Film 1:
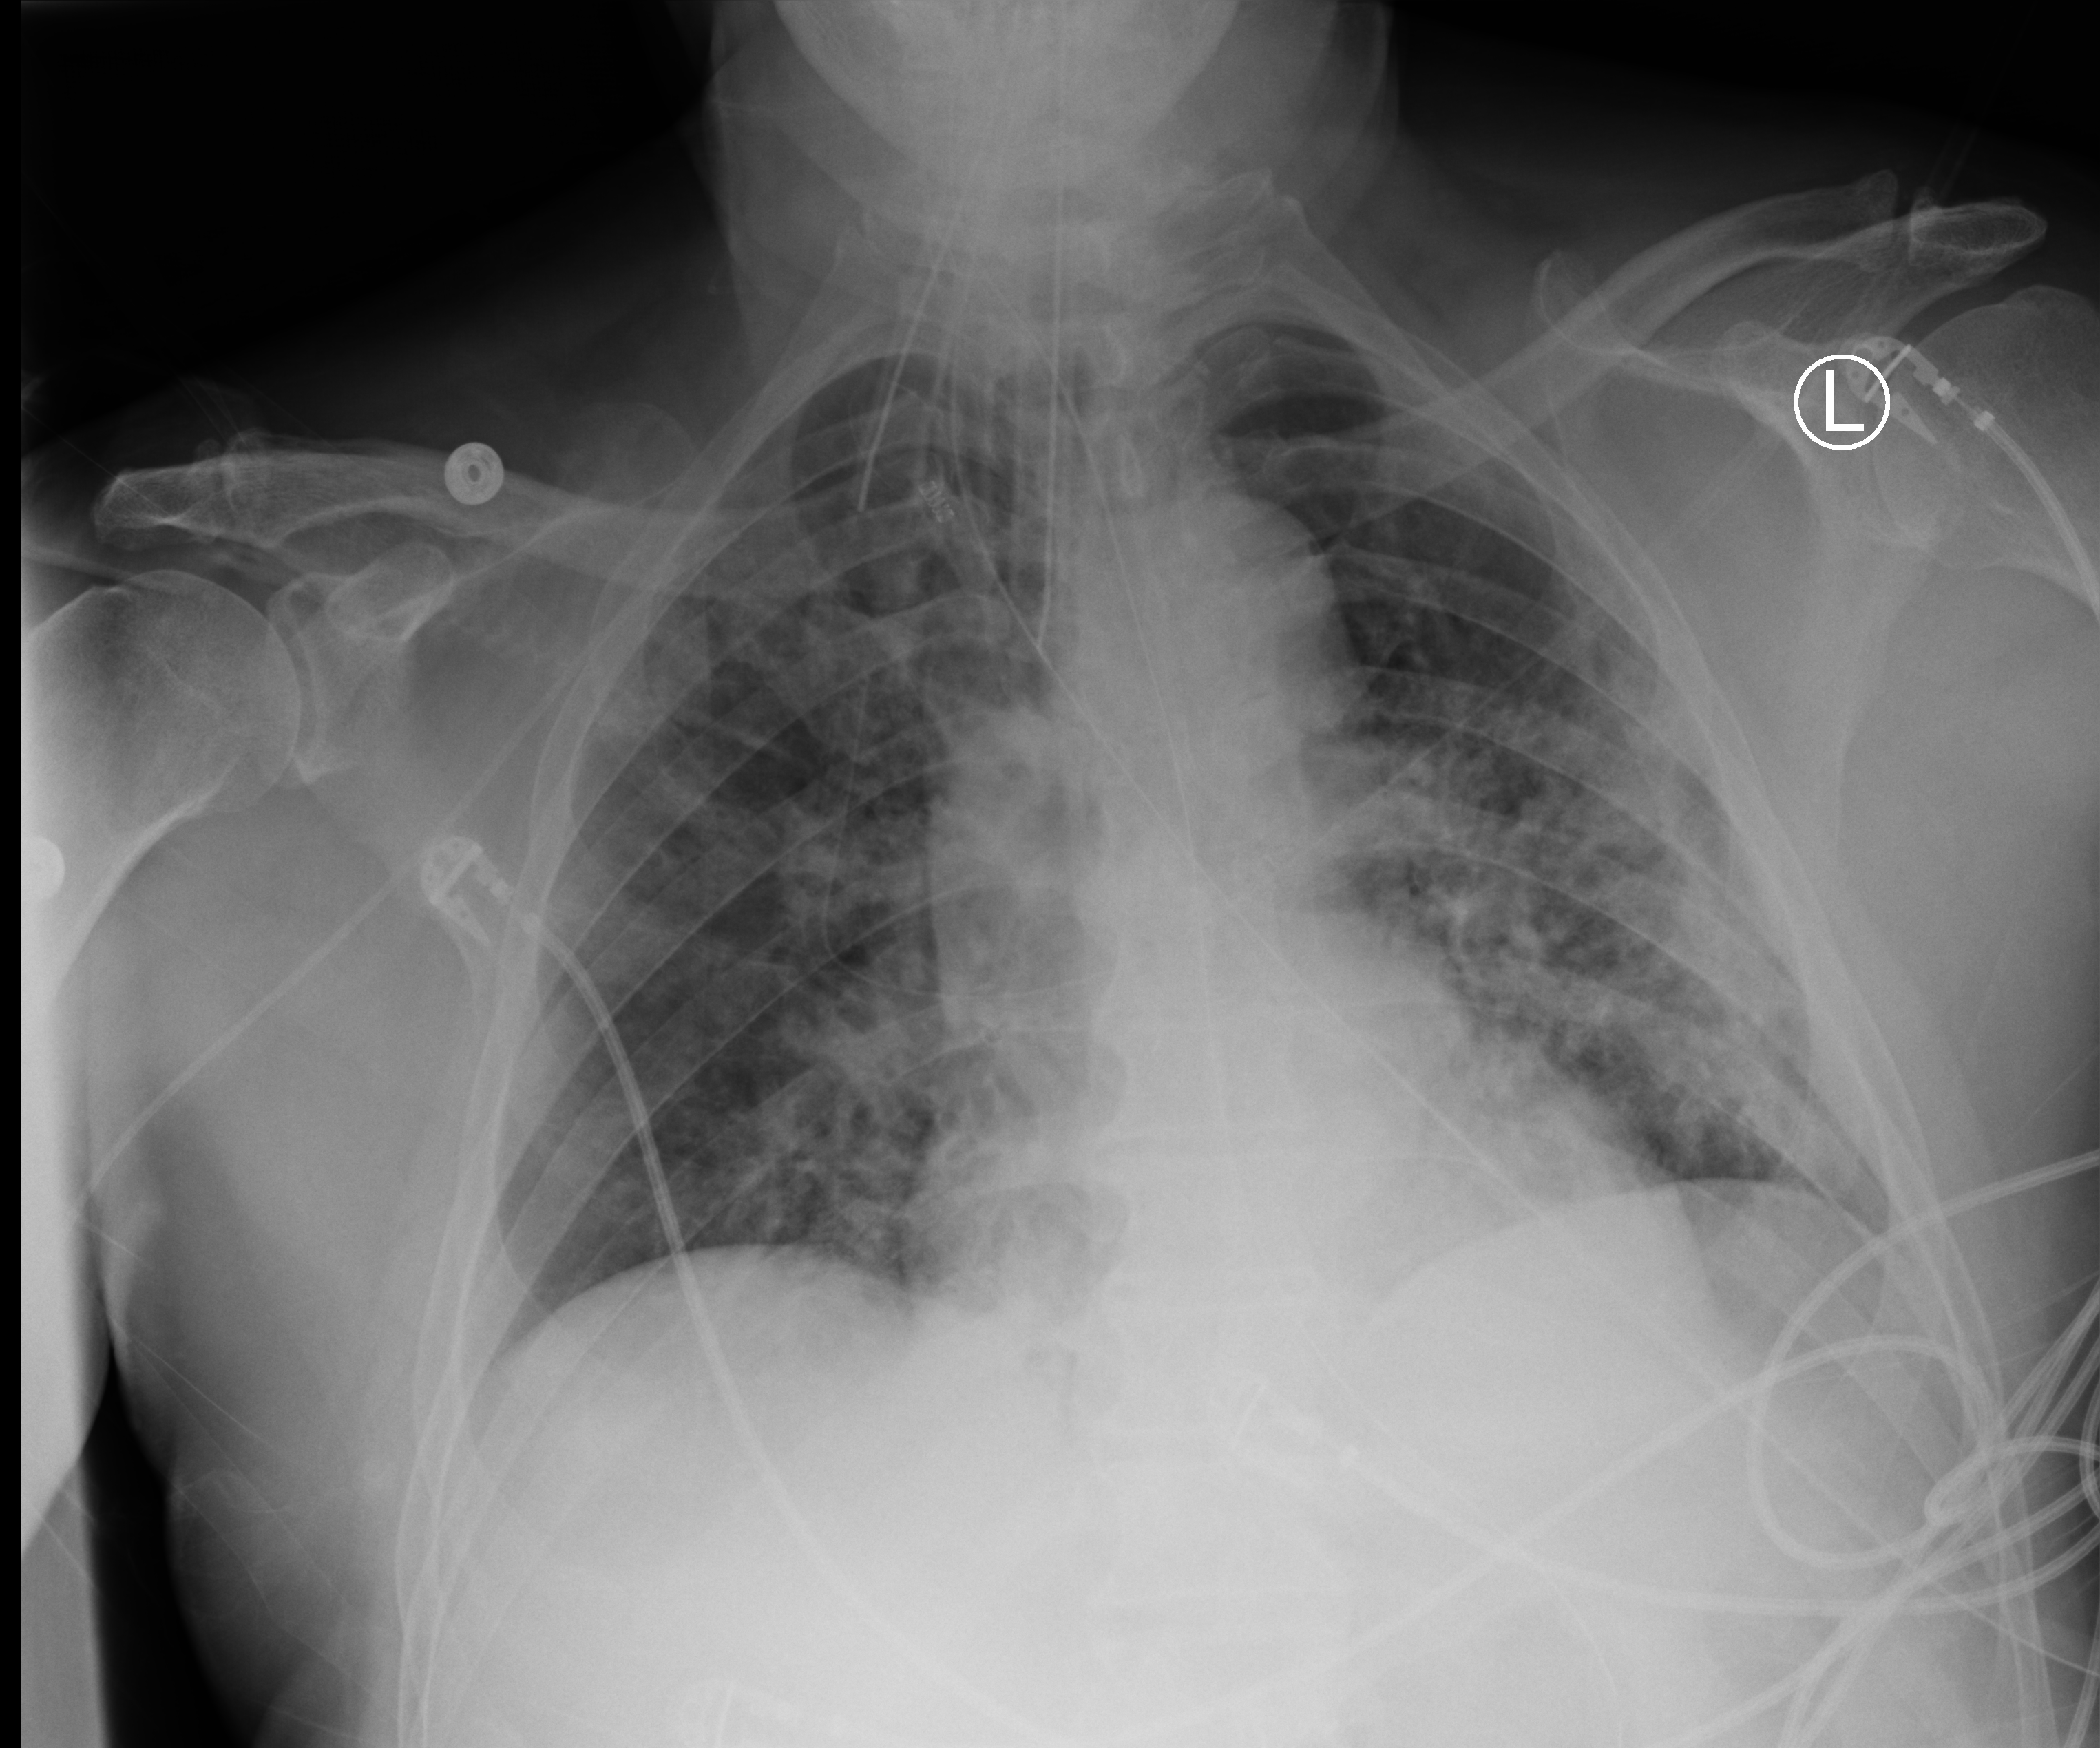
Frontal chest radiograph.
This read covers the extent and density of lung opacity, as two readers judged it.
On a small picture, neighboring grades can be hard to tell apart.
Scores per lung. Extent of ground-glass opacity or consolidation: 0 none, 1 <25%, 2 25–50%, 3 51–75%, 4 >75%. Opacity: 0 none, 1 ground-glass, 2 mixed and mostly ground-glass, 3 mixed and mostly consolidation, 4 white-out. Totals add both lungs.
Reader 1: extent right 3, left 3 (total 6); opacity right 2, left 3 (total 5).
Reader 2: extent right 3, left 3 (total 6); opacity right 3, left 3 (total 6).
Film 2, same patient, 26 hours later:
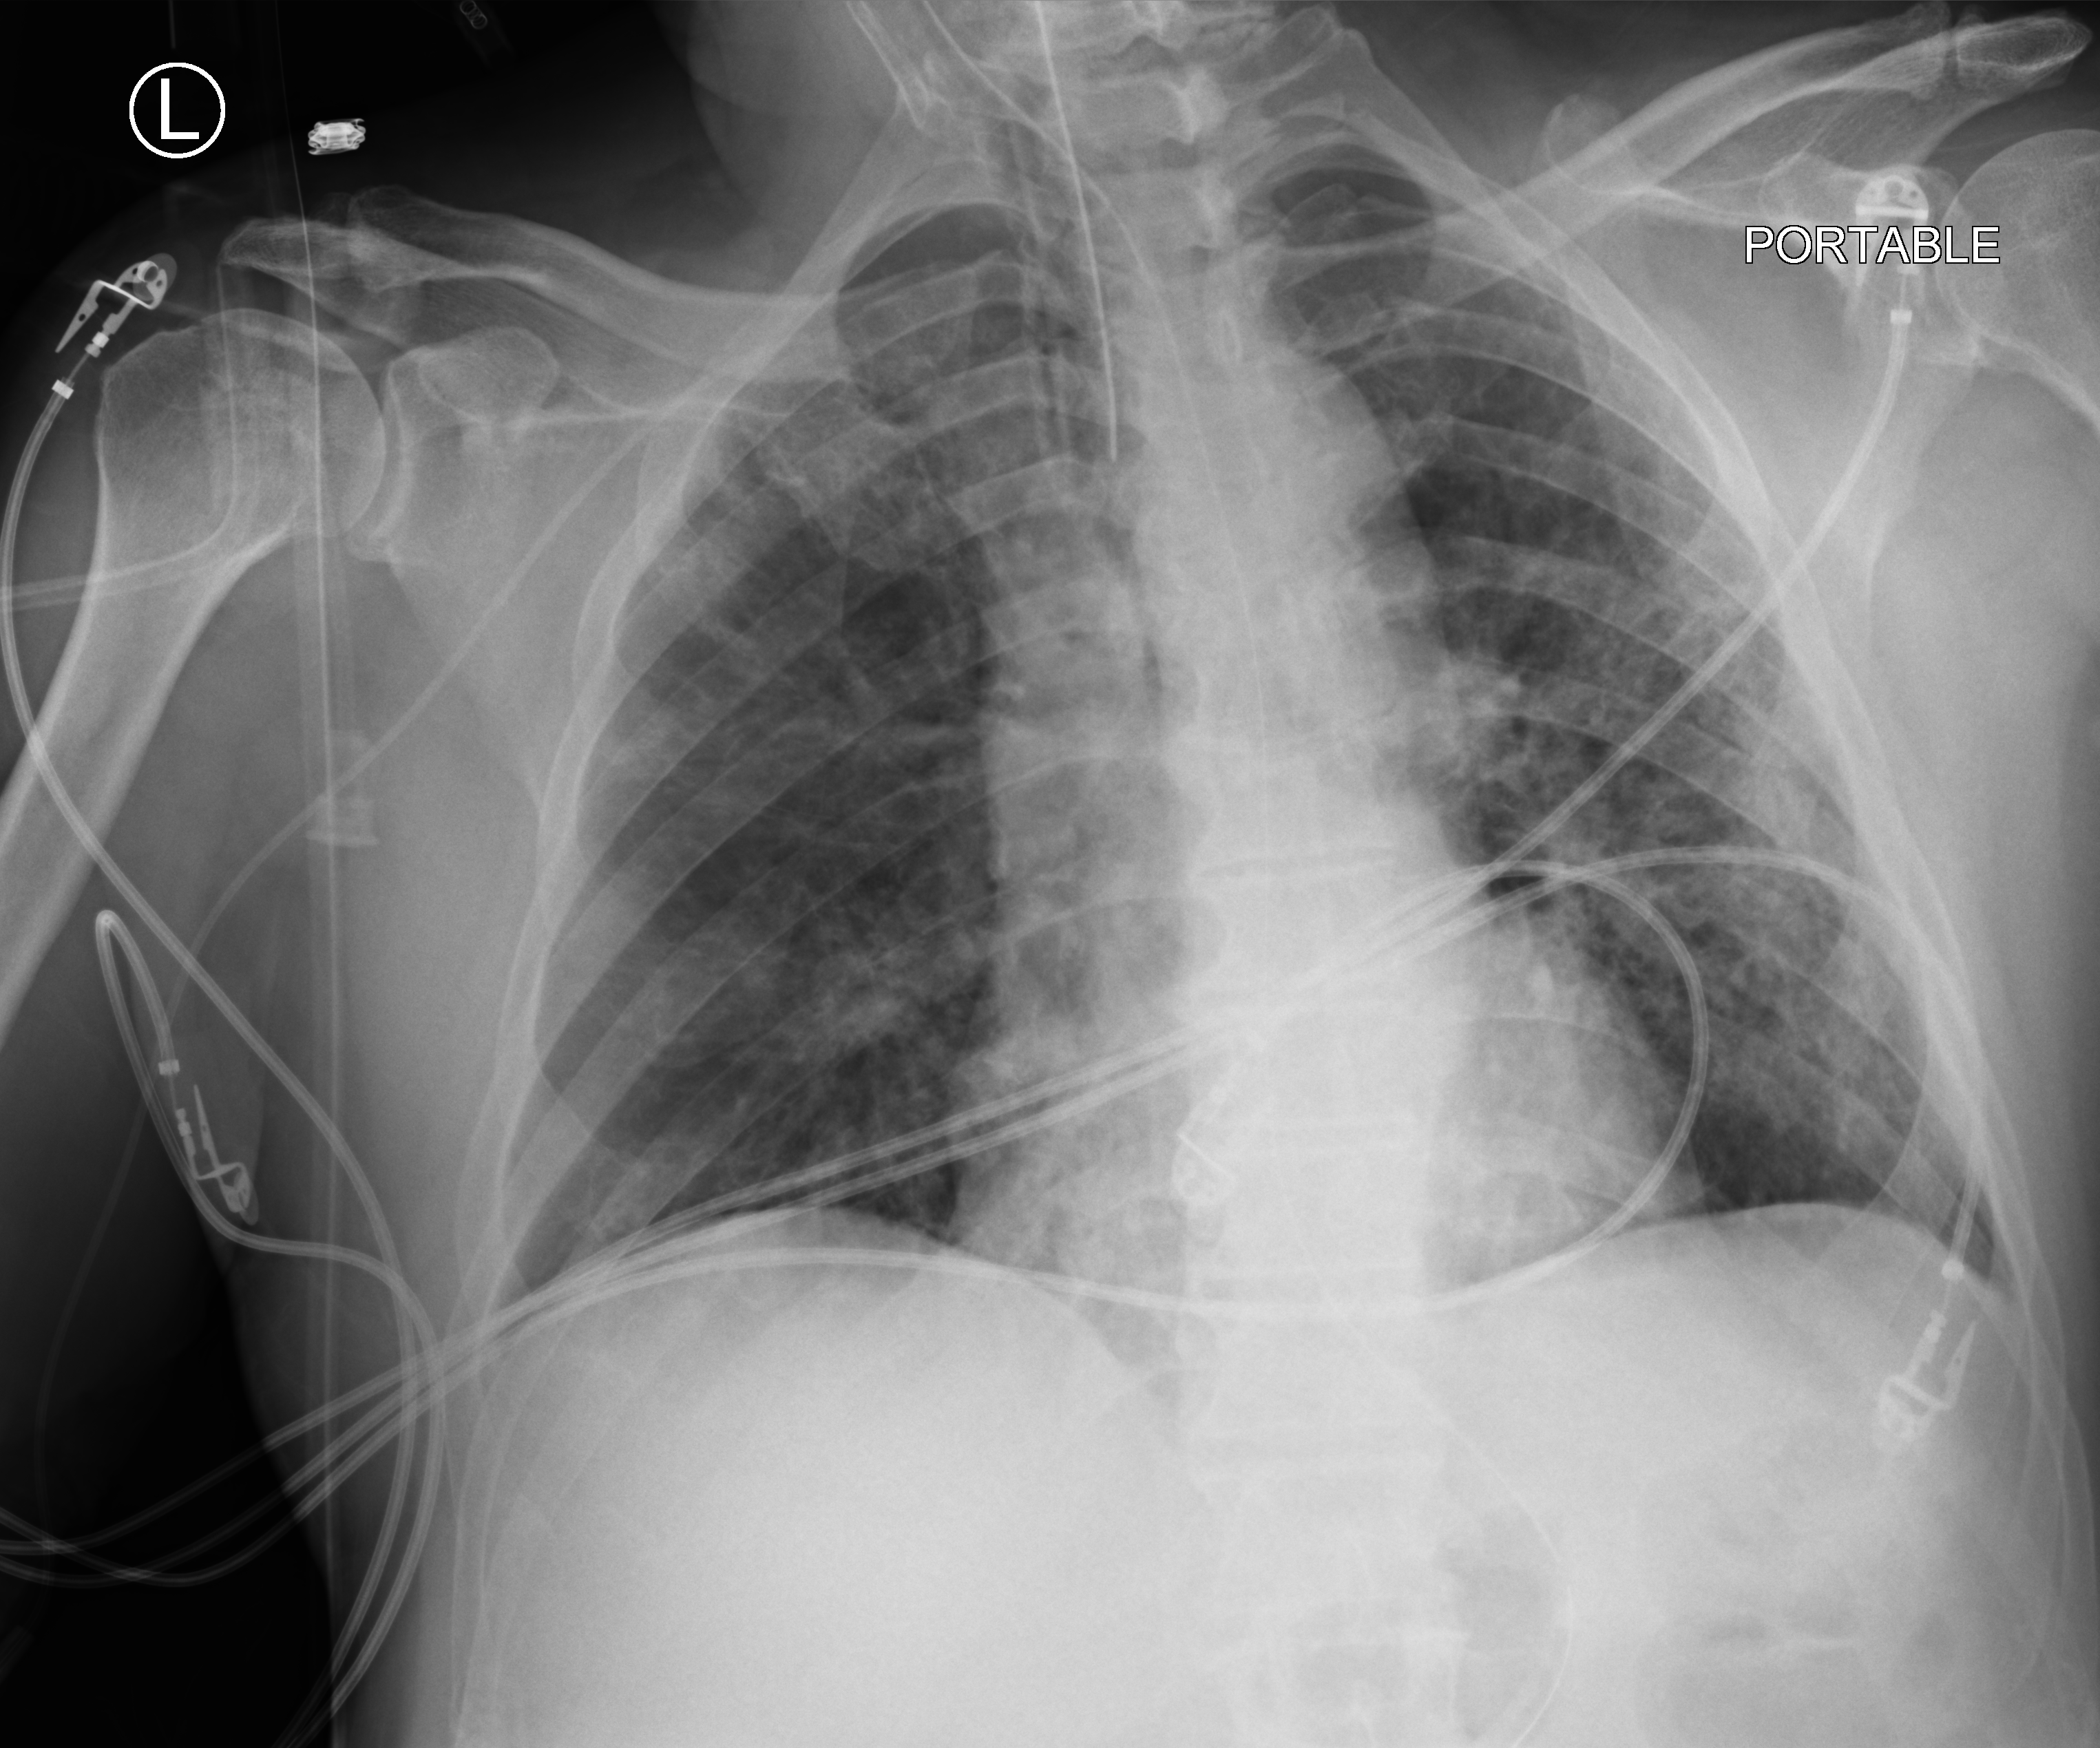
Reader 1: extent right 2, left 3 (total 5); opacity right 2, left 2 (total 4).
Reader 2: extent right 2, left 2 (total 4); opacity right 2, left 2 (total 4).
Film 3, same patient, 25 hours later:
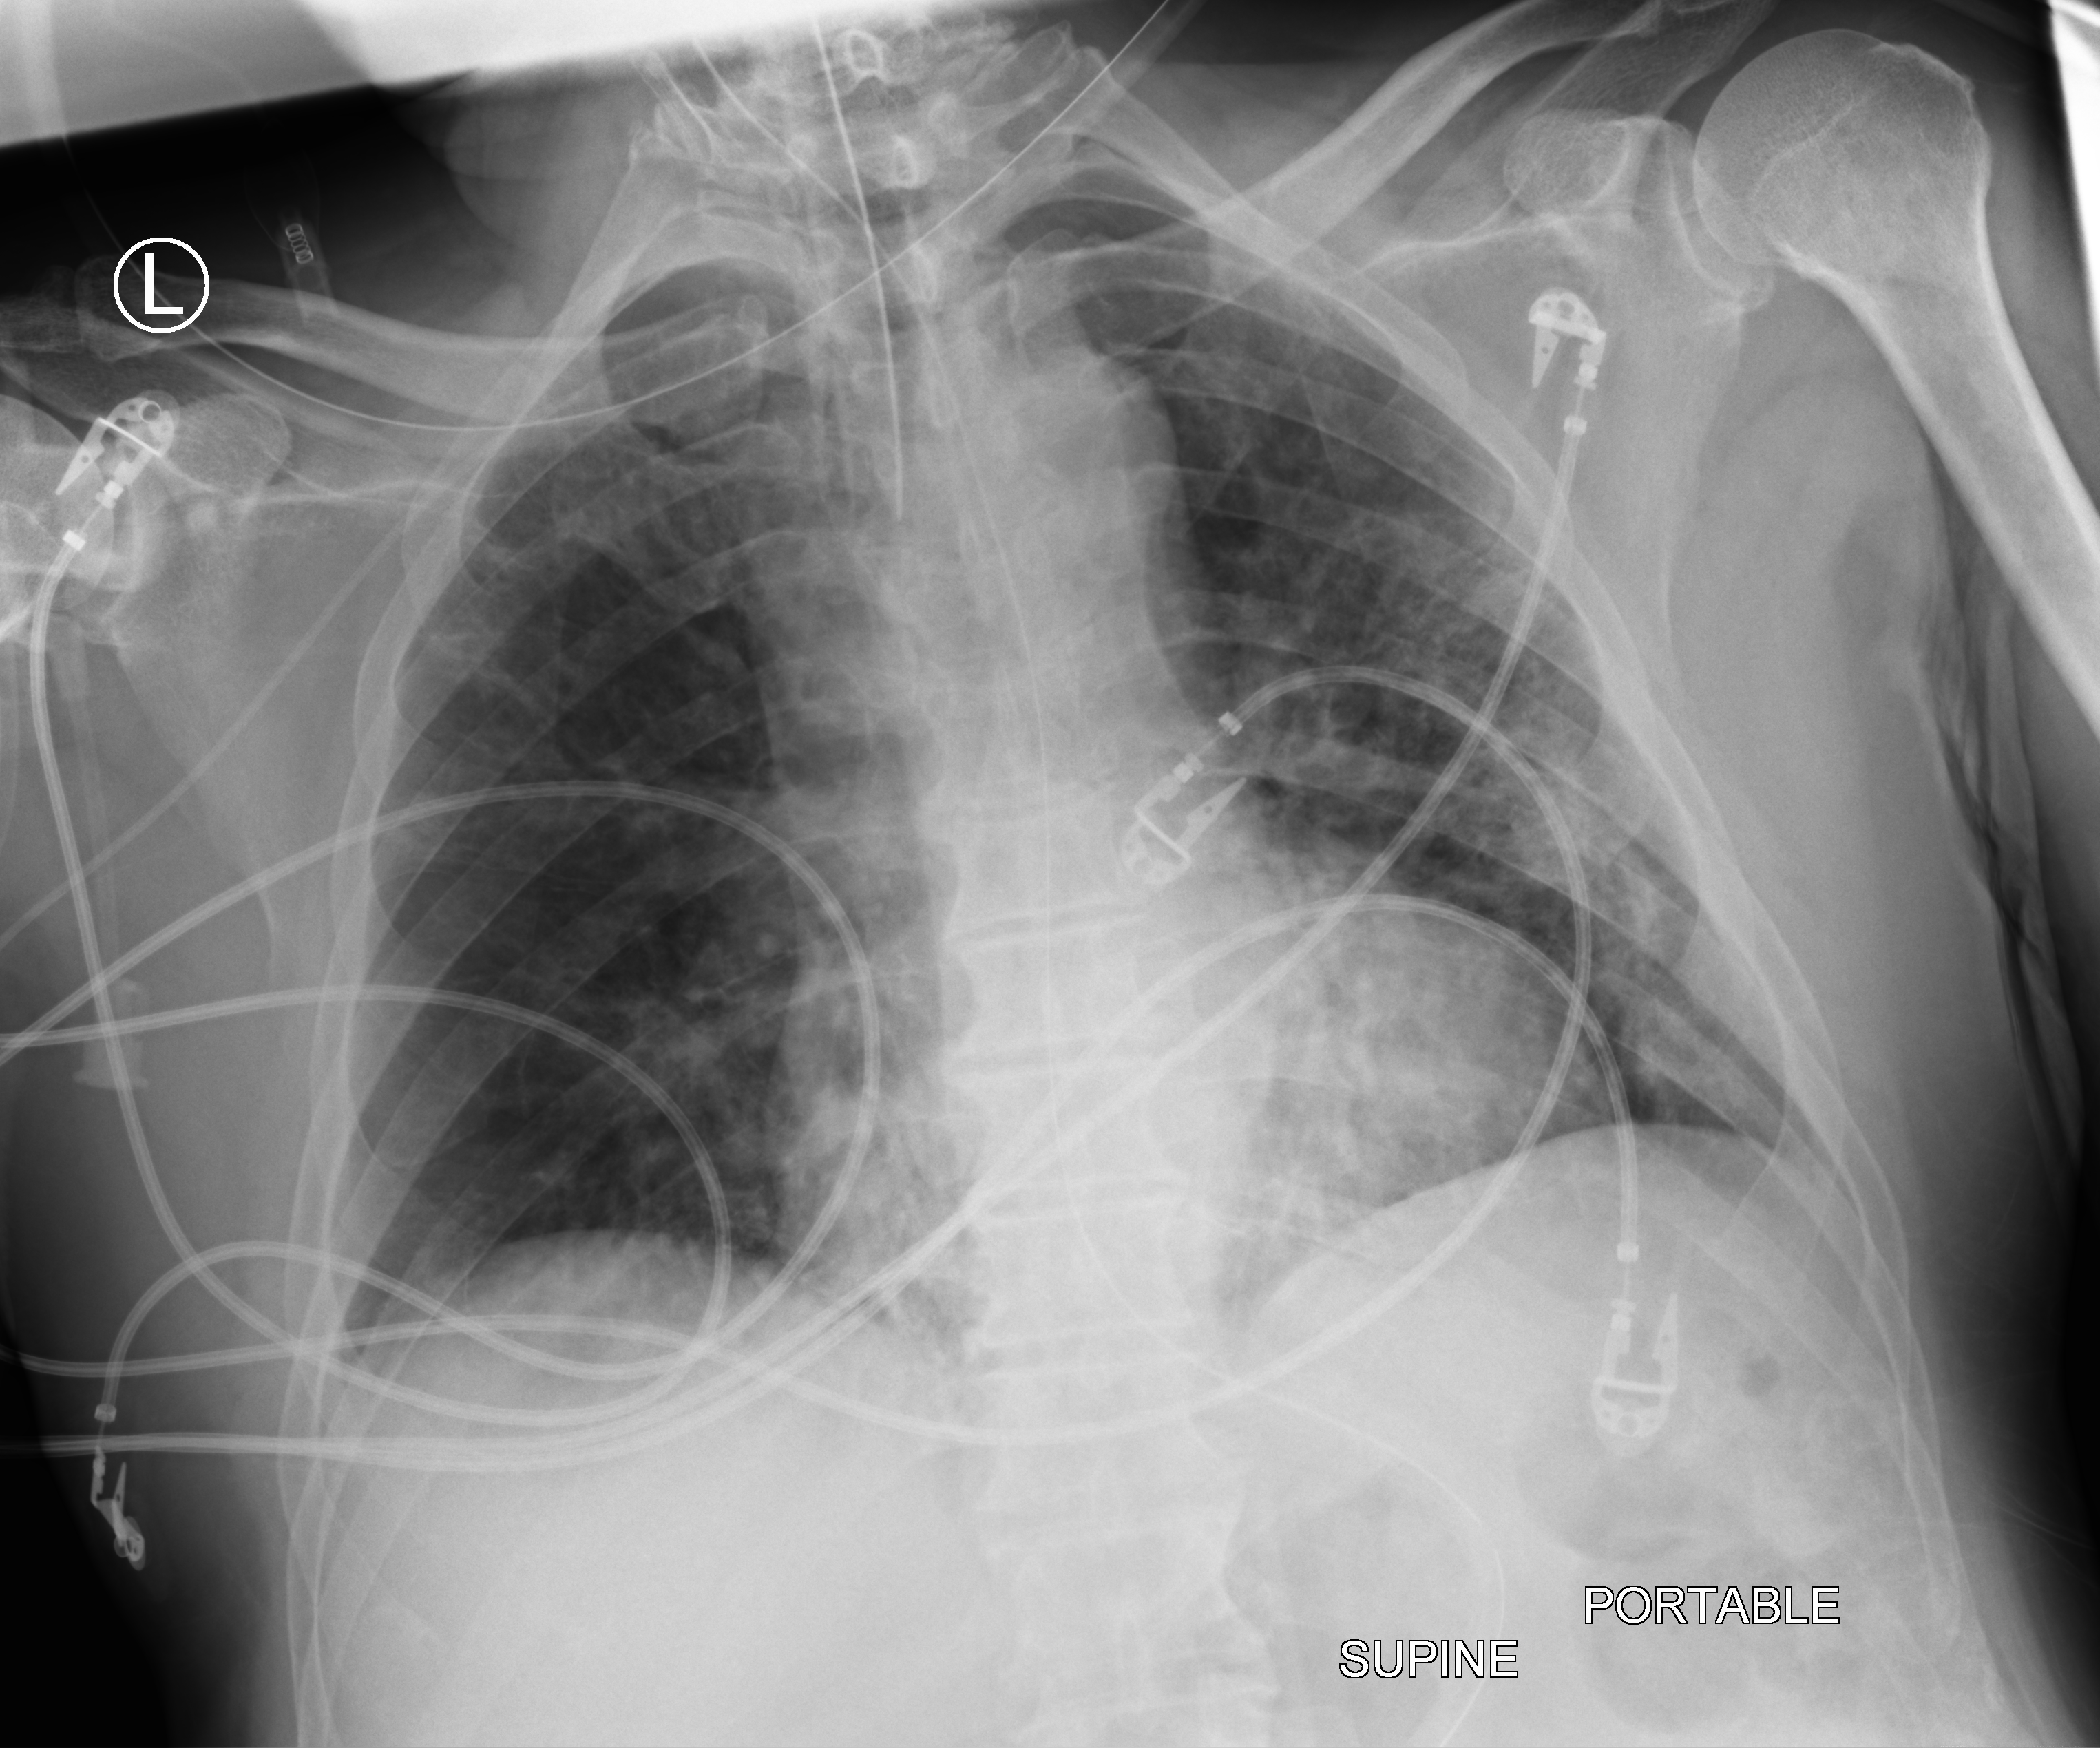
Reader 1: extent right 2, left 3 (total 5); opacity right 2, left 2 (total 4).
Reader 2: extent right 1, left 2 (total 3); opacity right 1, left 2 (total 3).
Mean total extent fell from 6 of 8 on the first film to 4 on the last.